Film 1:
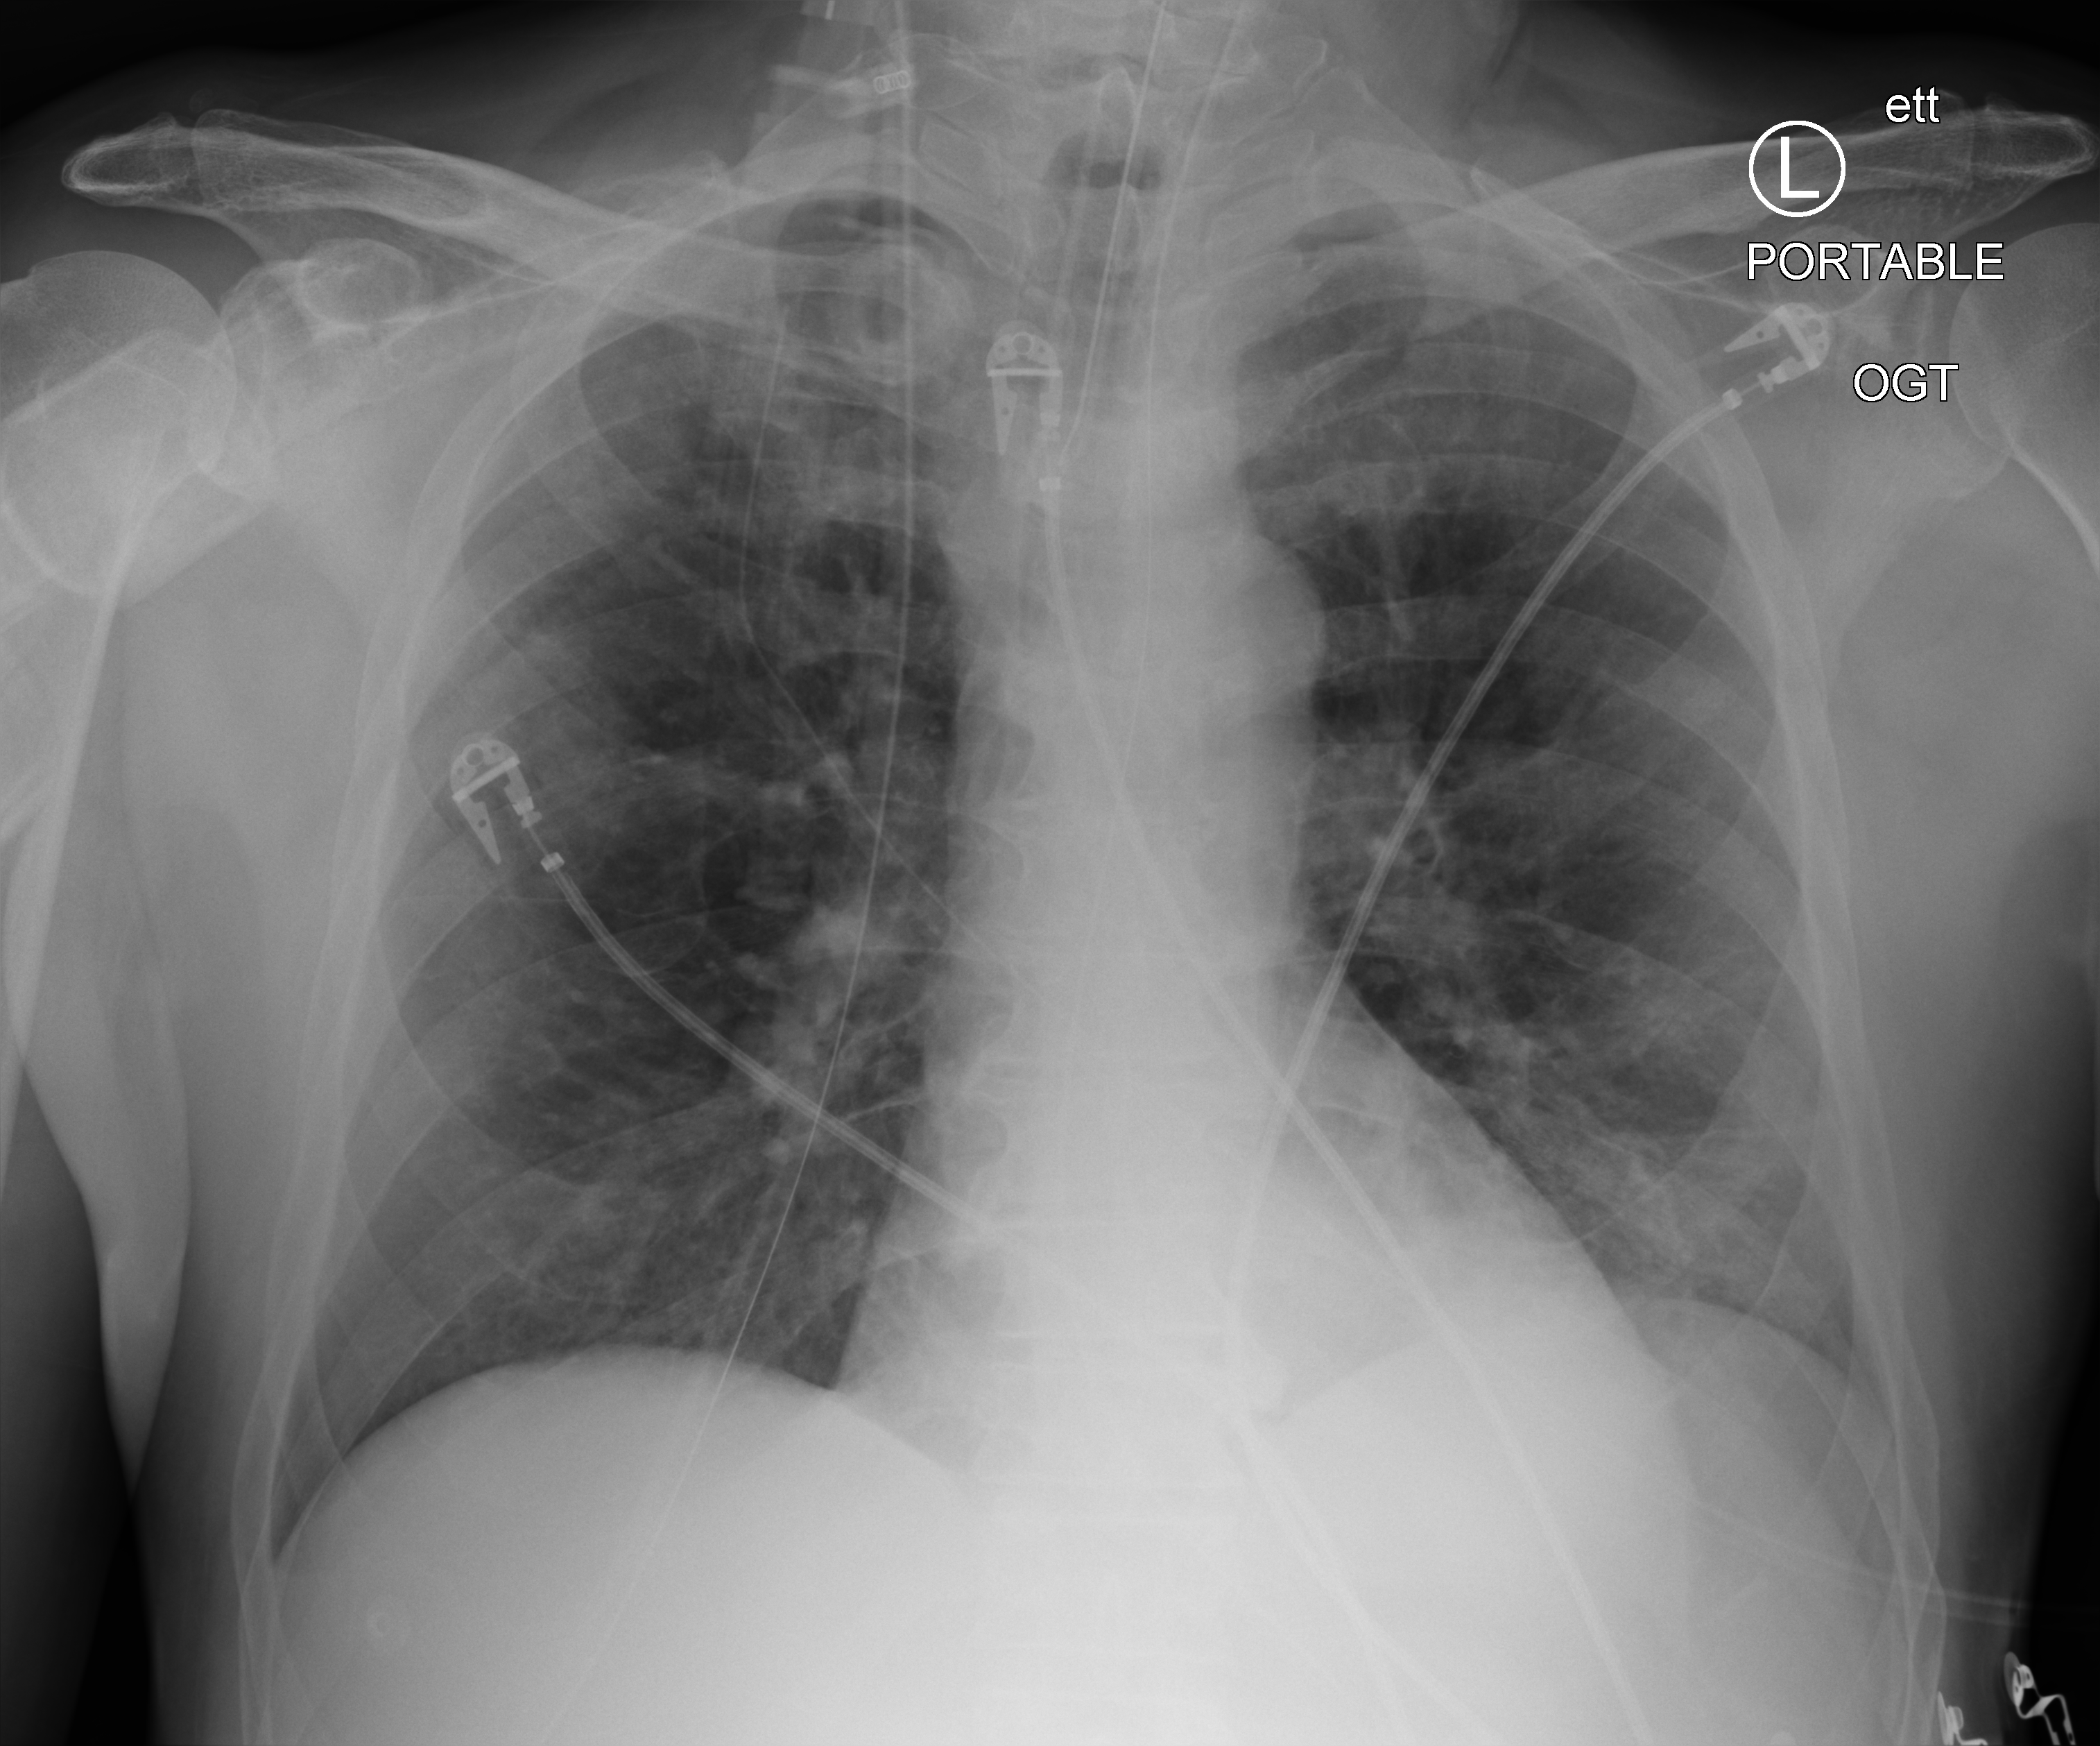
Frontal chest radiograph.
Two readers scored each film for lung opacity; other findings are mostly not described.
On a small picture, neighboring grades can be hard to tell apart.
Right lung: one reader saw ground-glass opacity, involving 51–75%; the other saw mixed opacity, mostly ground-glass, involving over 75%. Left lung: mixed opacity, mostly ground-glass, involving 51–100% (readers differ).
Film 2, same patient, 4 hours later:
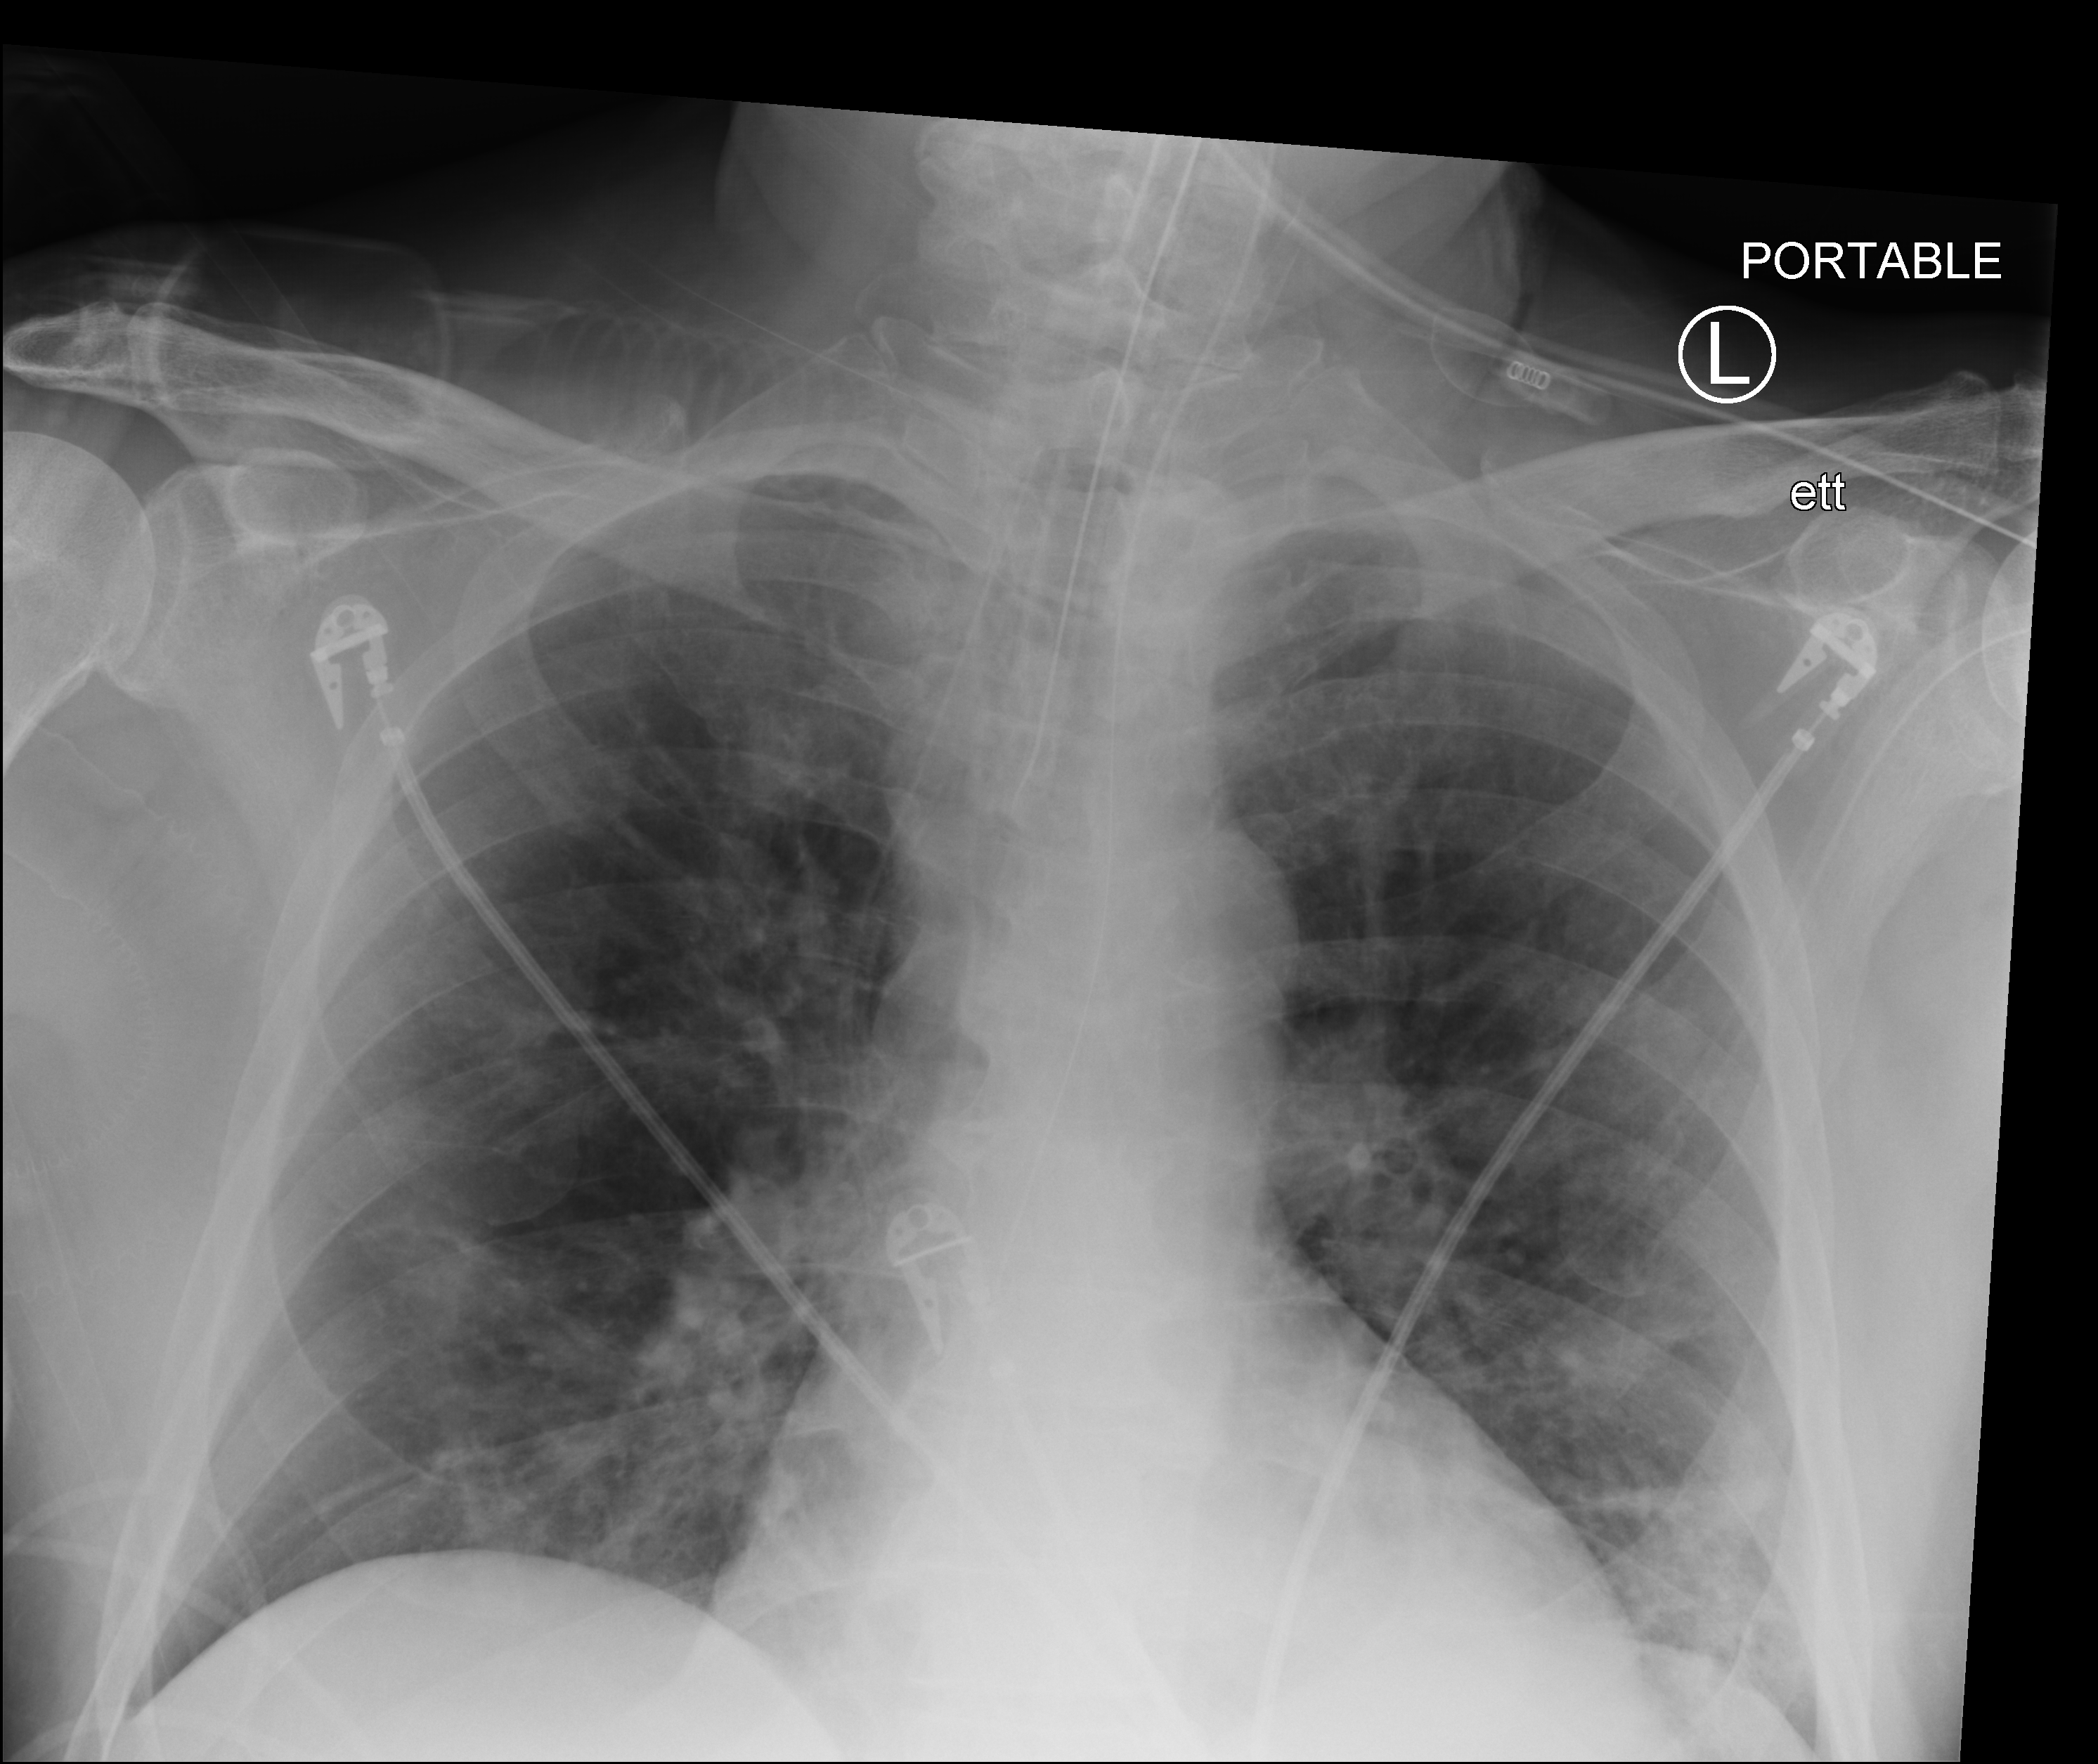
Right lung: one reader saw ground-glass opacity, involving 51–75%; the other saw mixed opacity, mostly ground-glass, involving over 75%. Left lung: one reader saw ground-glass opacity, involving 51–75%; the other saw mixed opacity, mostly ground-glass, involving over 75%.
The first and last films have the same mean total extent, 7 of 8.